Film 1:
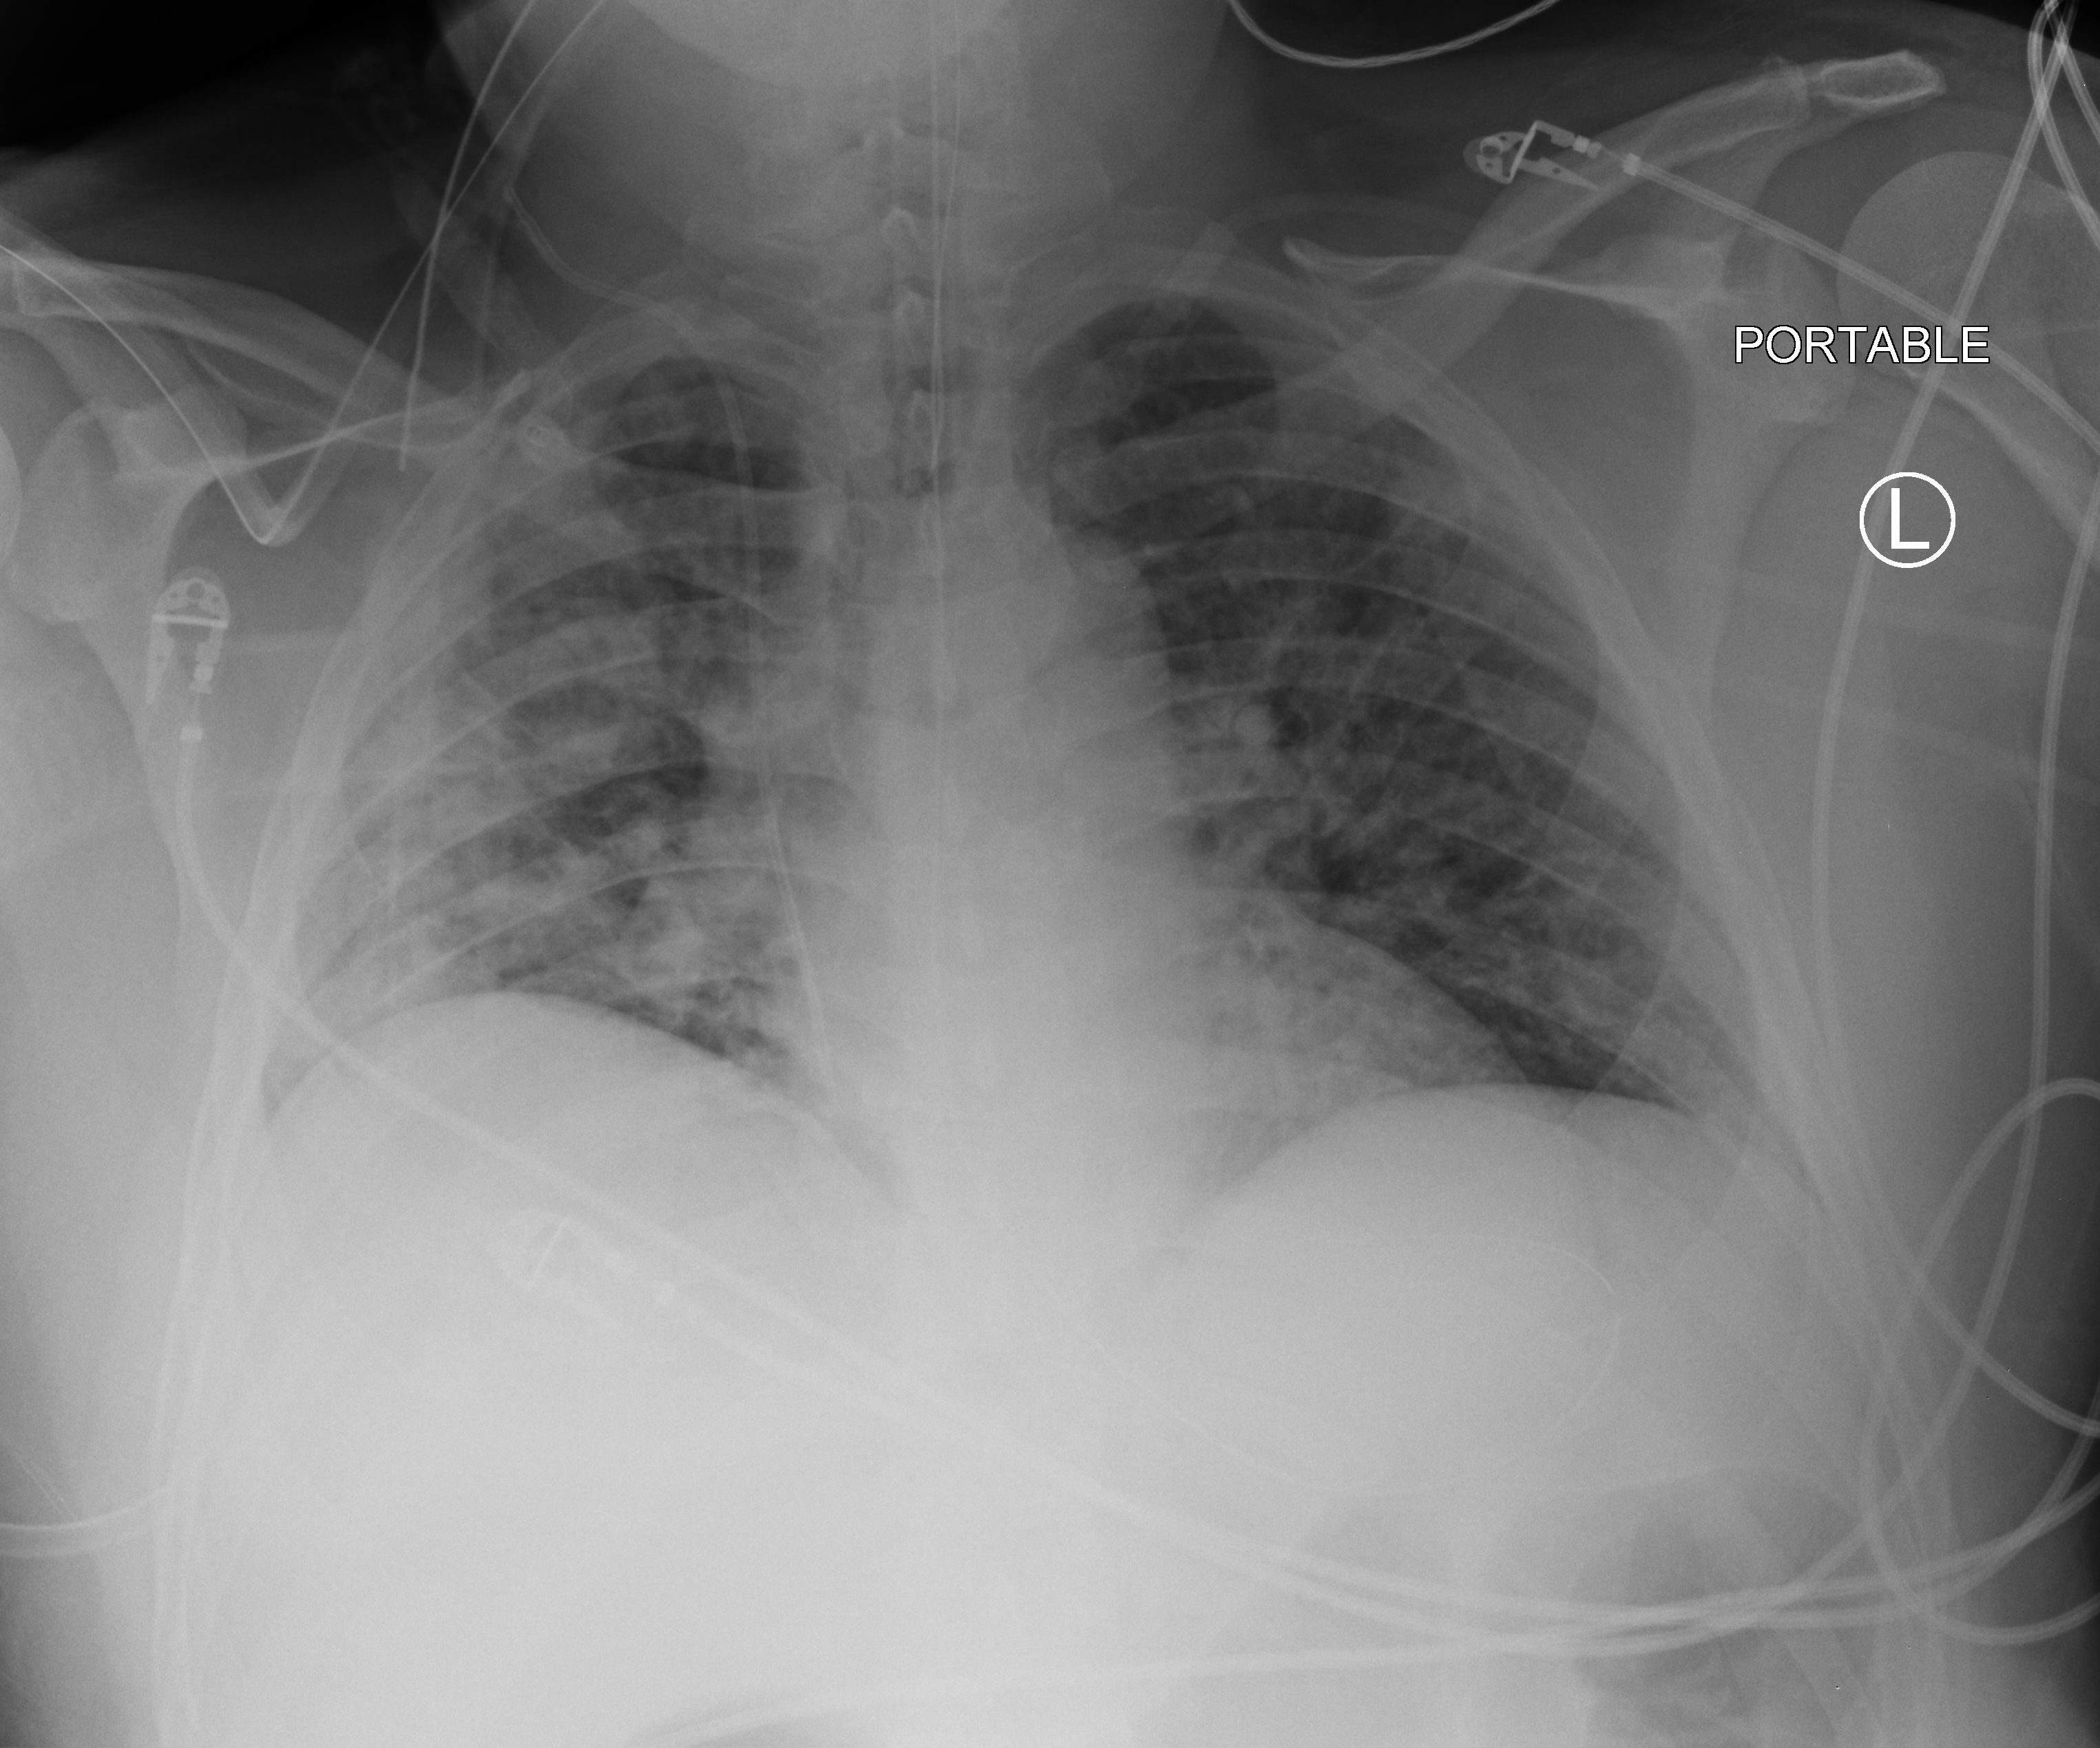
Frontal chest radiograph.
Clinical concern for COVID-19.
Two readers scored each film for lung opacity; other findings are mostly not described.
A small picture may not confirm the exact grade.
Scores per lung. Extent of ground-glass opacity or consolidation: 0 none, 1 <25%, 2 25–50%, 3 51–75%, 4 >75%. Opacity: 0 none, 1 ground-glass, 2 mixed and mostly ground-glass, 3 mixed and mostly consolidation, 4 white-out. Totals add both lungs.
Reader 1: extent right 3, left 2 (total 5); opacity right 3, left 1 (total 4).
Reader 2: extent right 3, left 2 (total 5); opacity right 3, left 1 (total 4).
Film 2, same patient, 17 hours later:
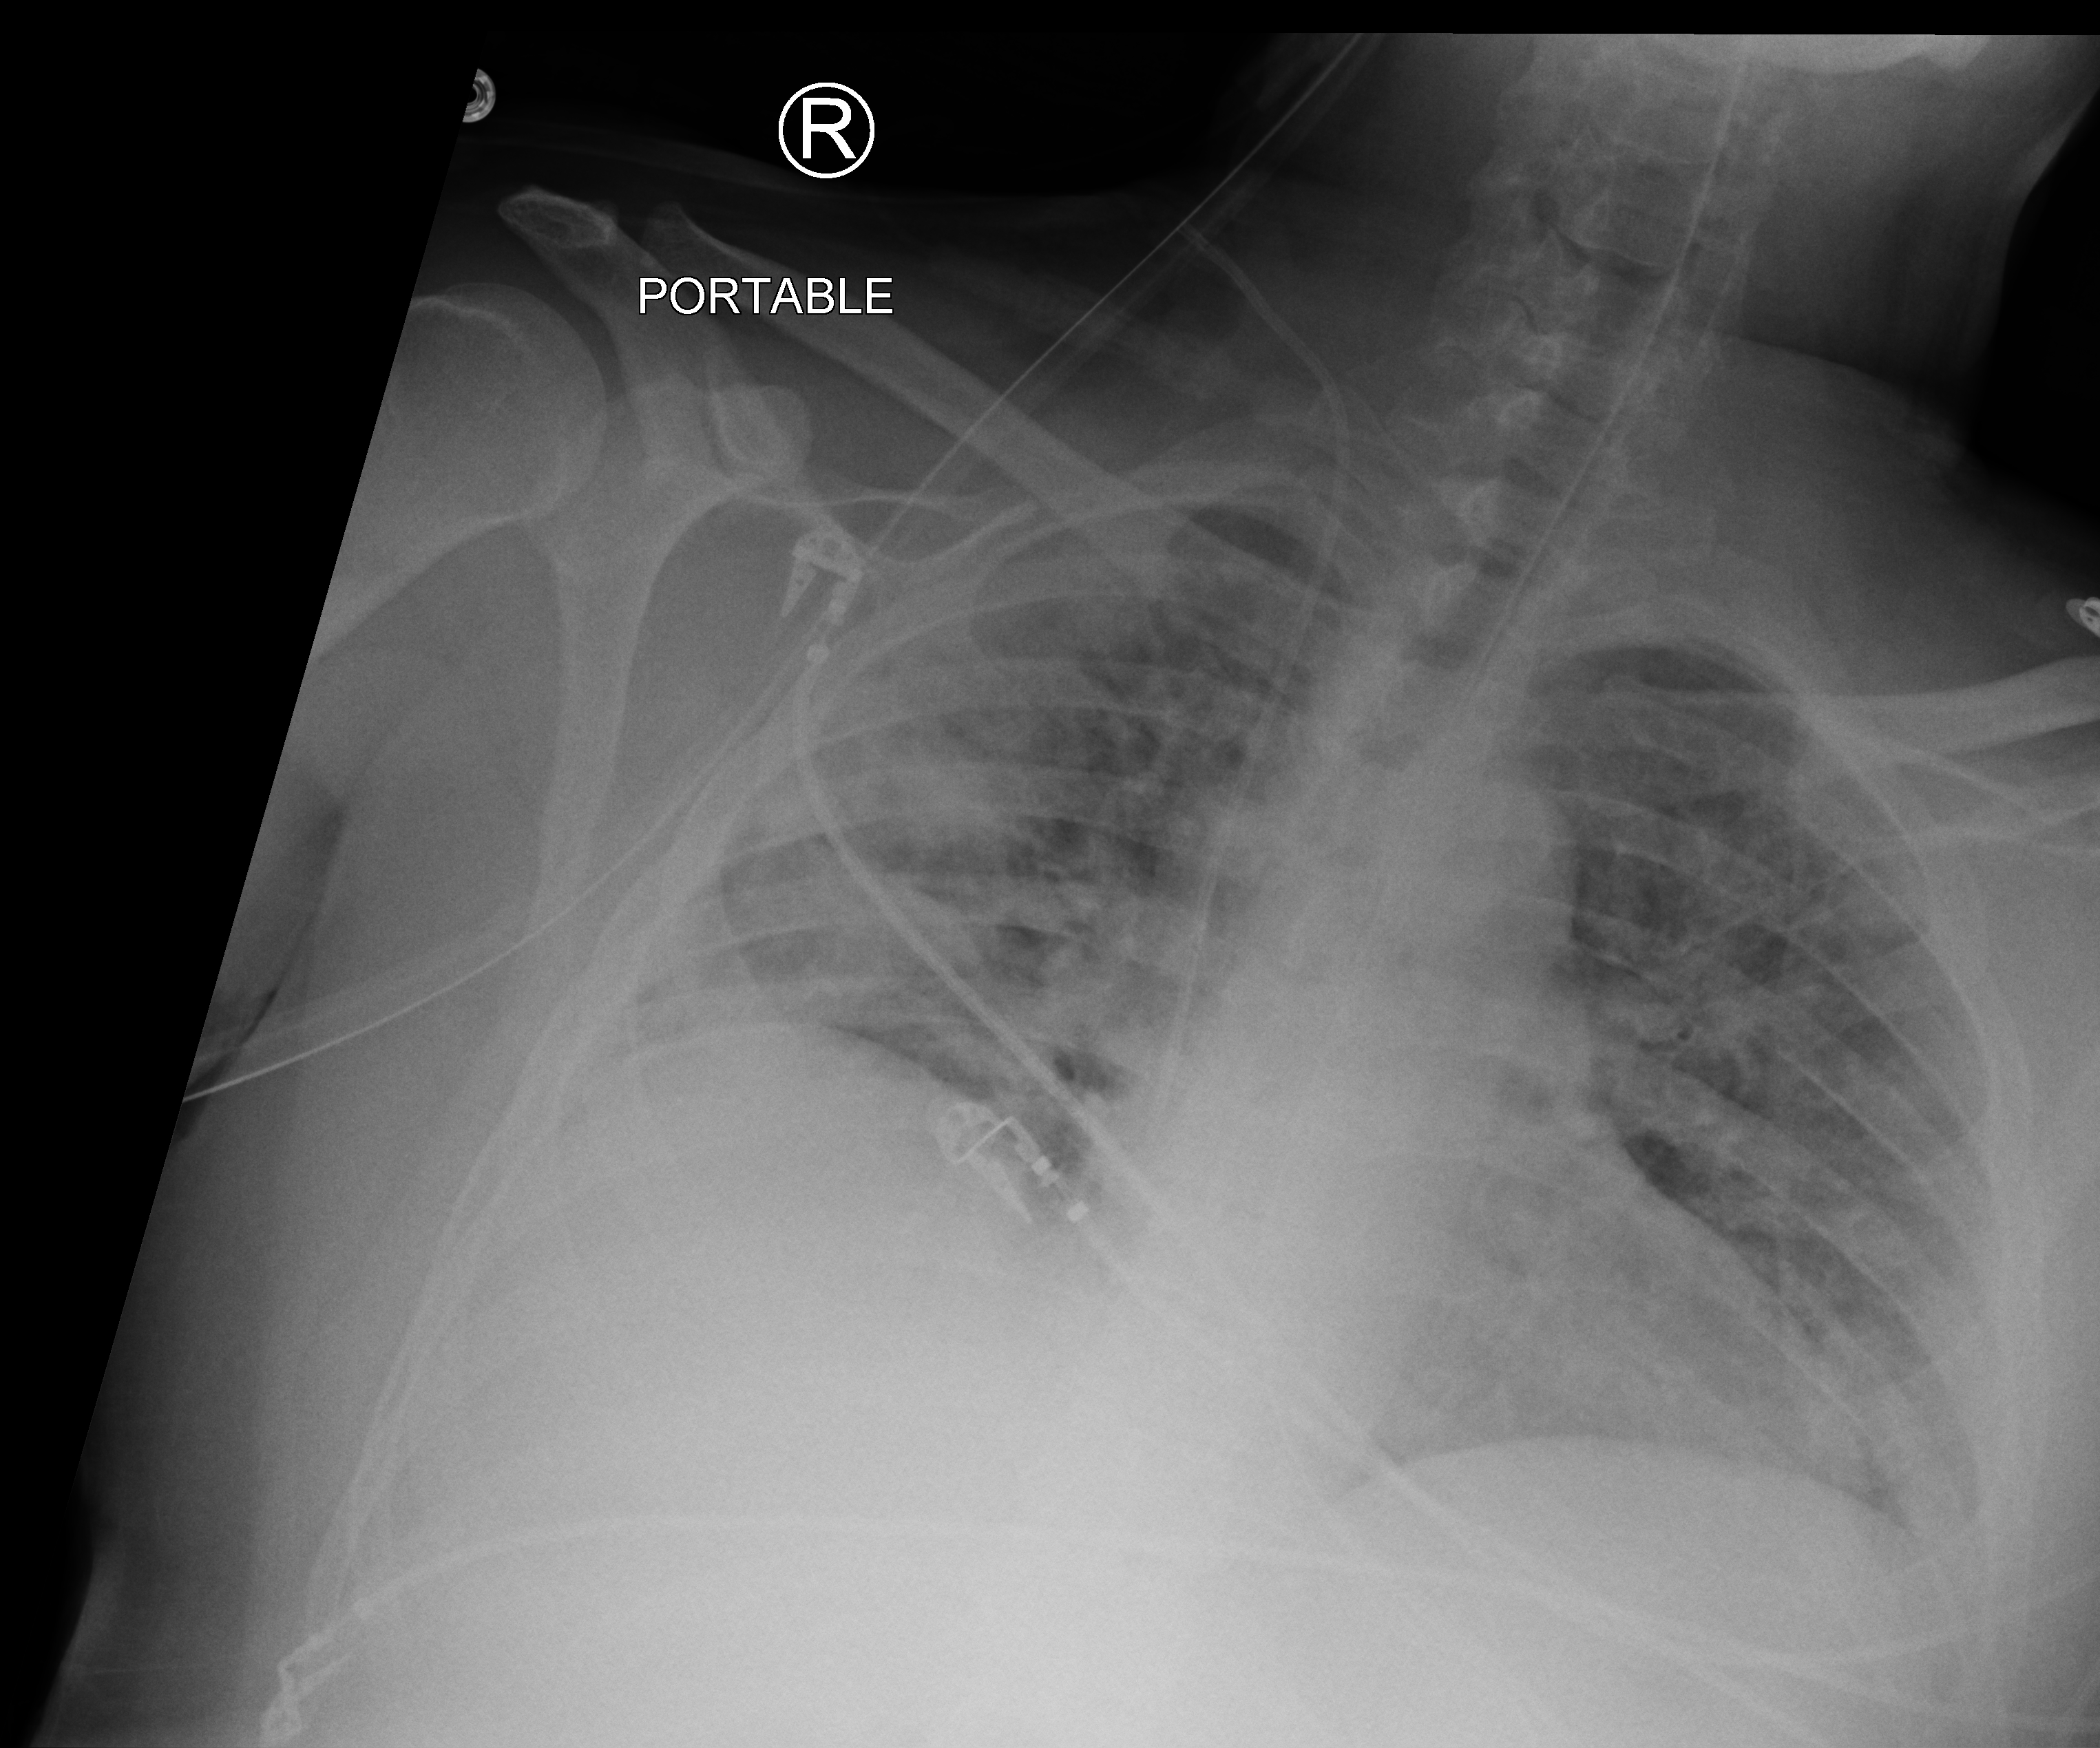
Reader 1: extent right 3, left 3 (total 6); opacity right 2, left 1 (total 3).
Reader 2: extent right 4, left 2 (total 6); opacity right 2, left 1 (total 3).
Mean total extent rose from 5 of 8 on the first film to 6 on the last.